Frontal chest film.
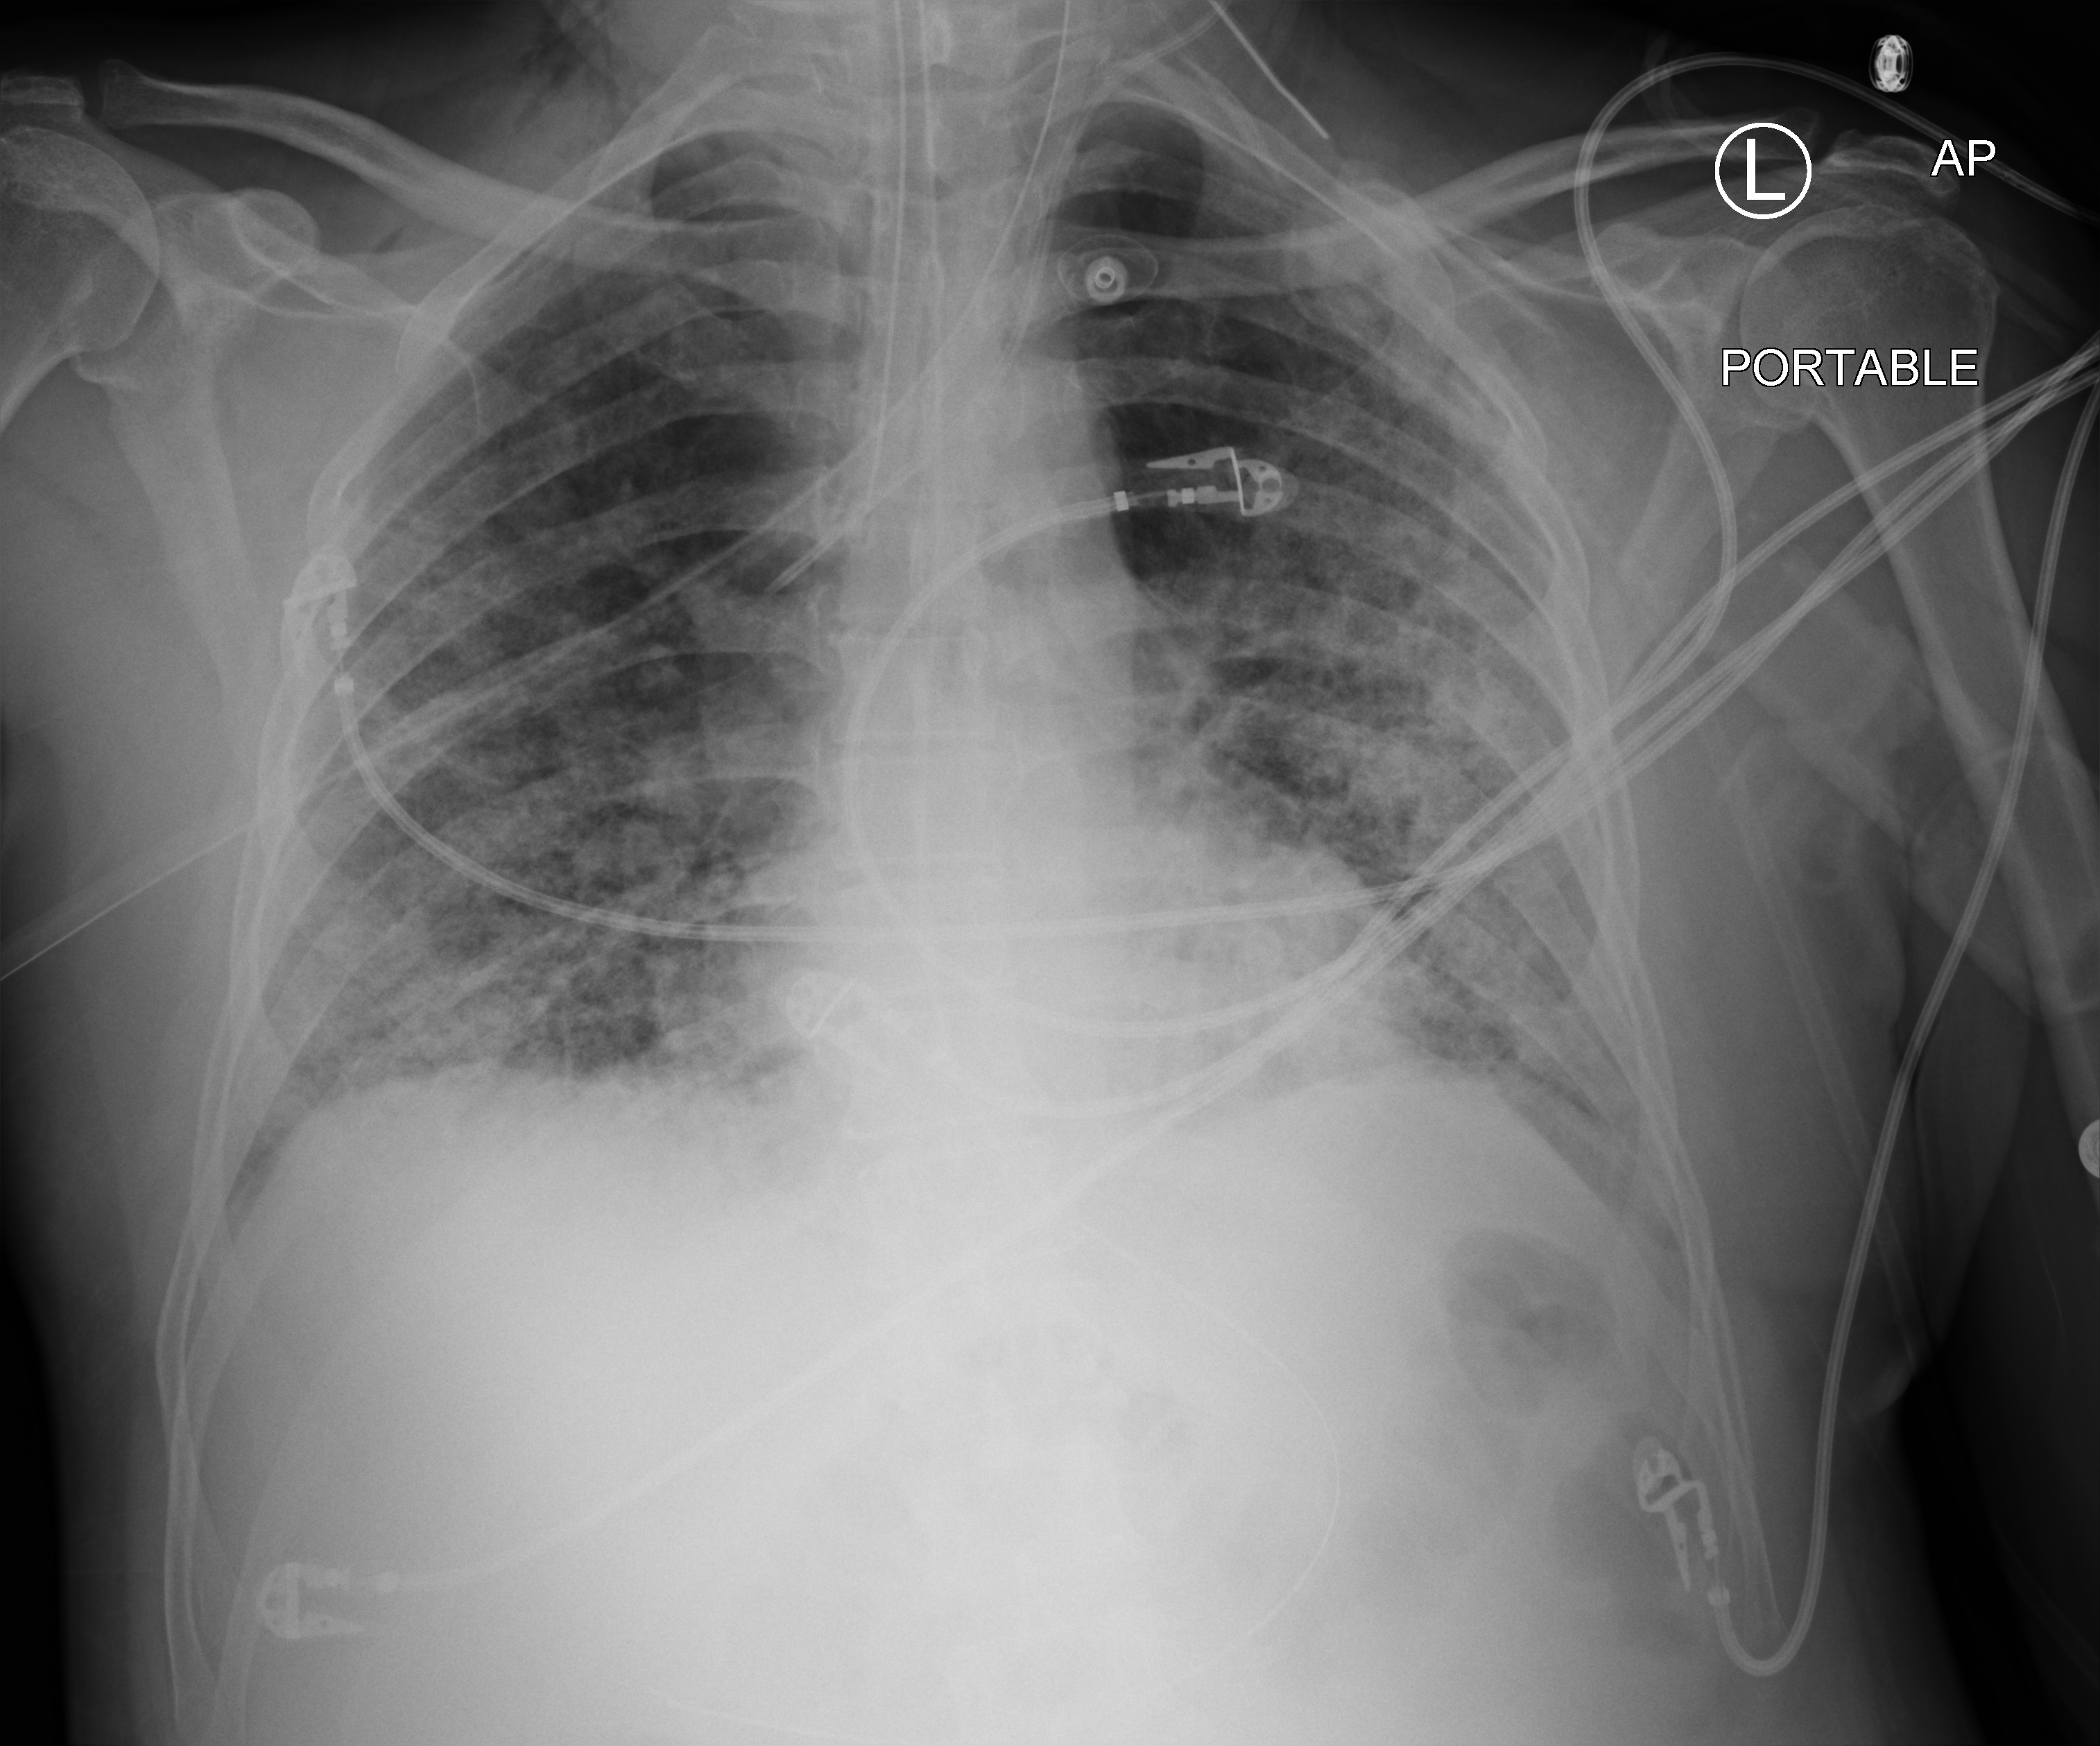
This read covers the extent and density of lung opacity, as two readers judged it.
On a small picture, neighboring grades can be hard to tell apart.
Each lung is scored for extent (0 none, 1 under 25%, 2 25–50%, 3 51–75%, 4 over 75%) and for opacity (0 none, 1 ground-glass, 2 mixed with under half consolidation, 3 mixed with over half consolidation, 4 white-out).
Reader 1: extent right 3, left 3 (total 6); opacity right 3, left 3 (total 6).
Reader 2: extent right 4, left 4 (total 8); opacity right 2, left 3 (total 5).